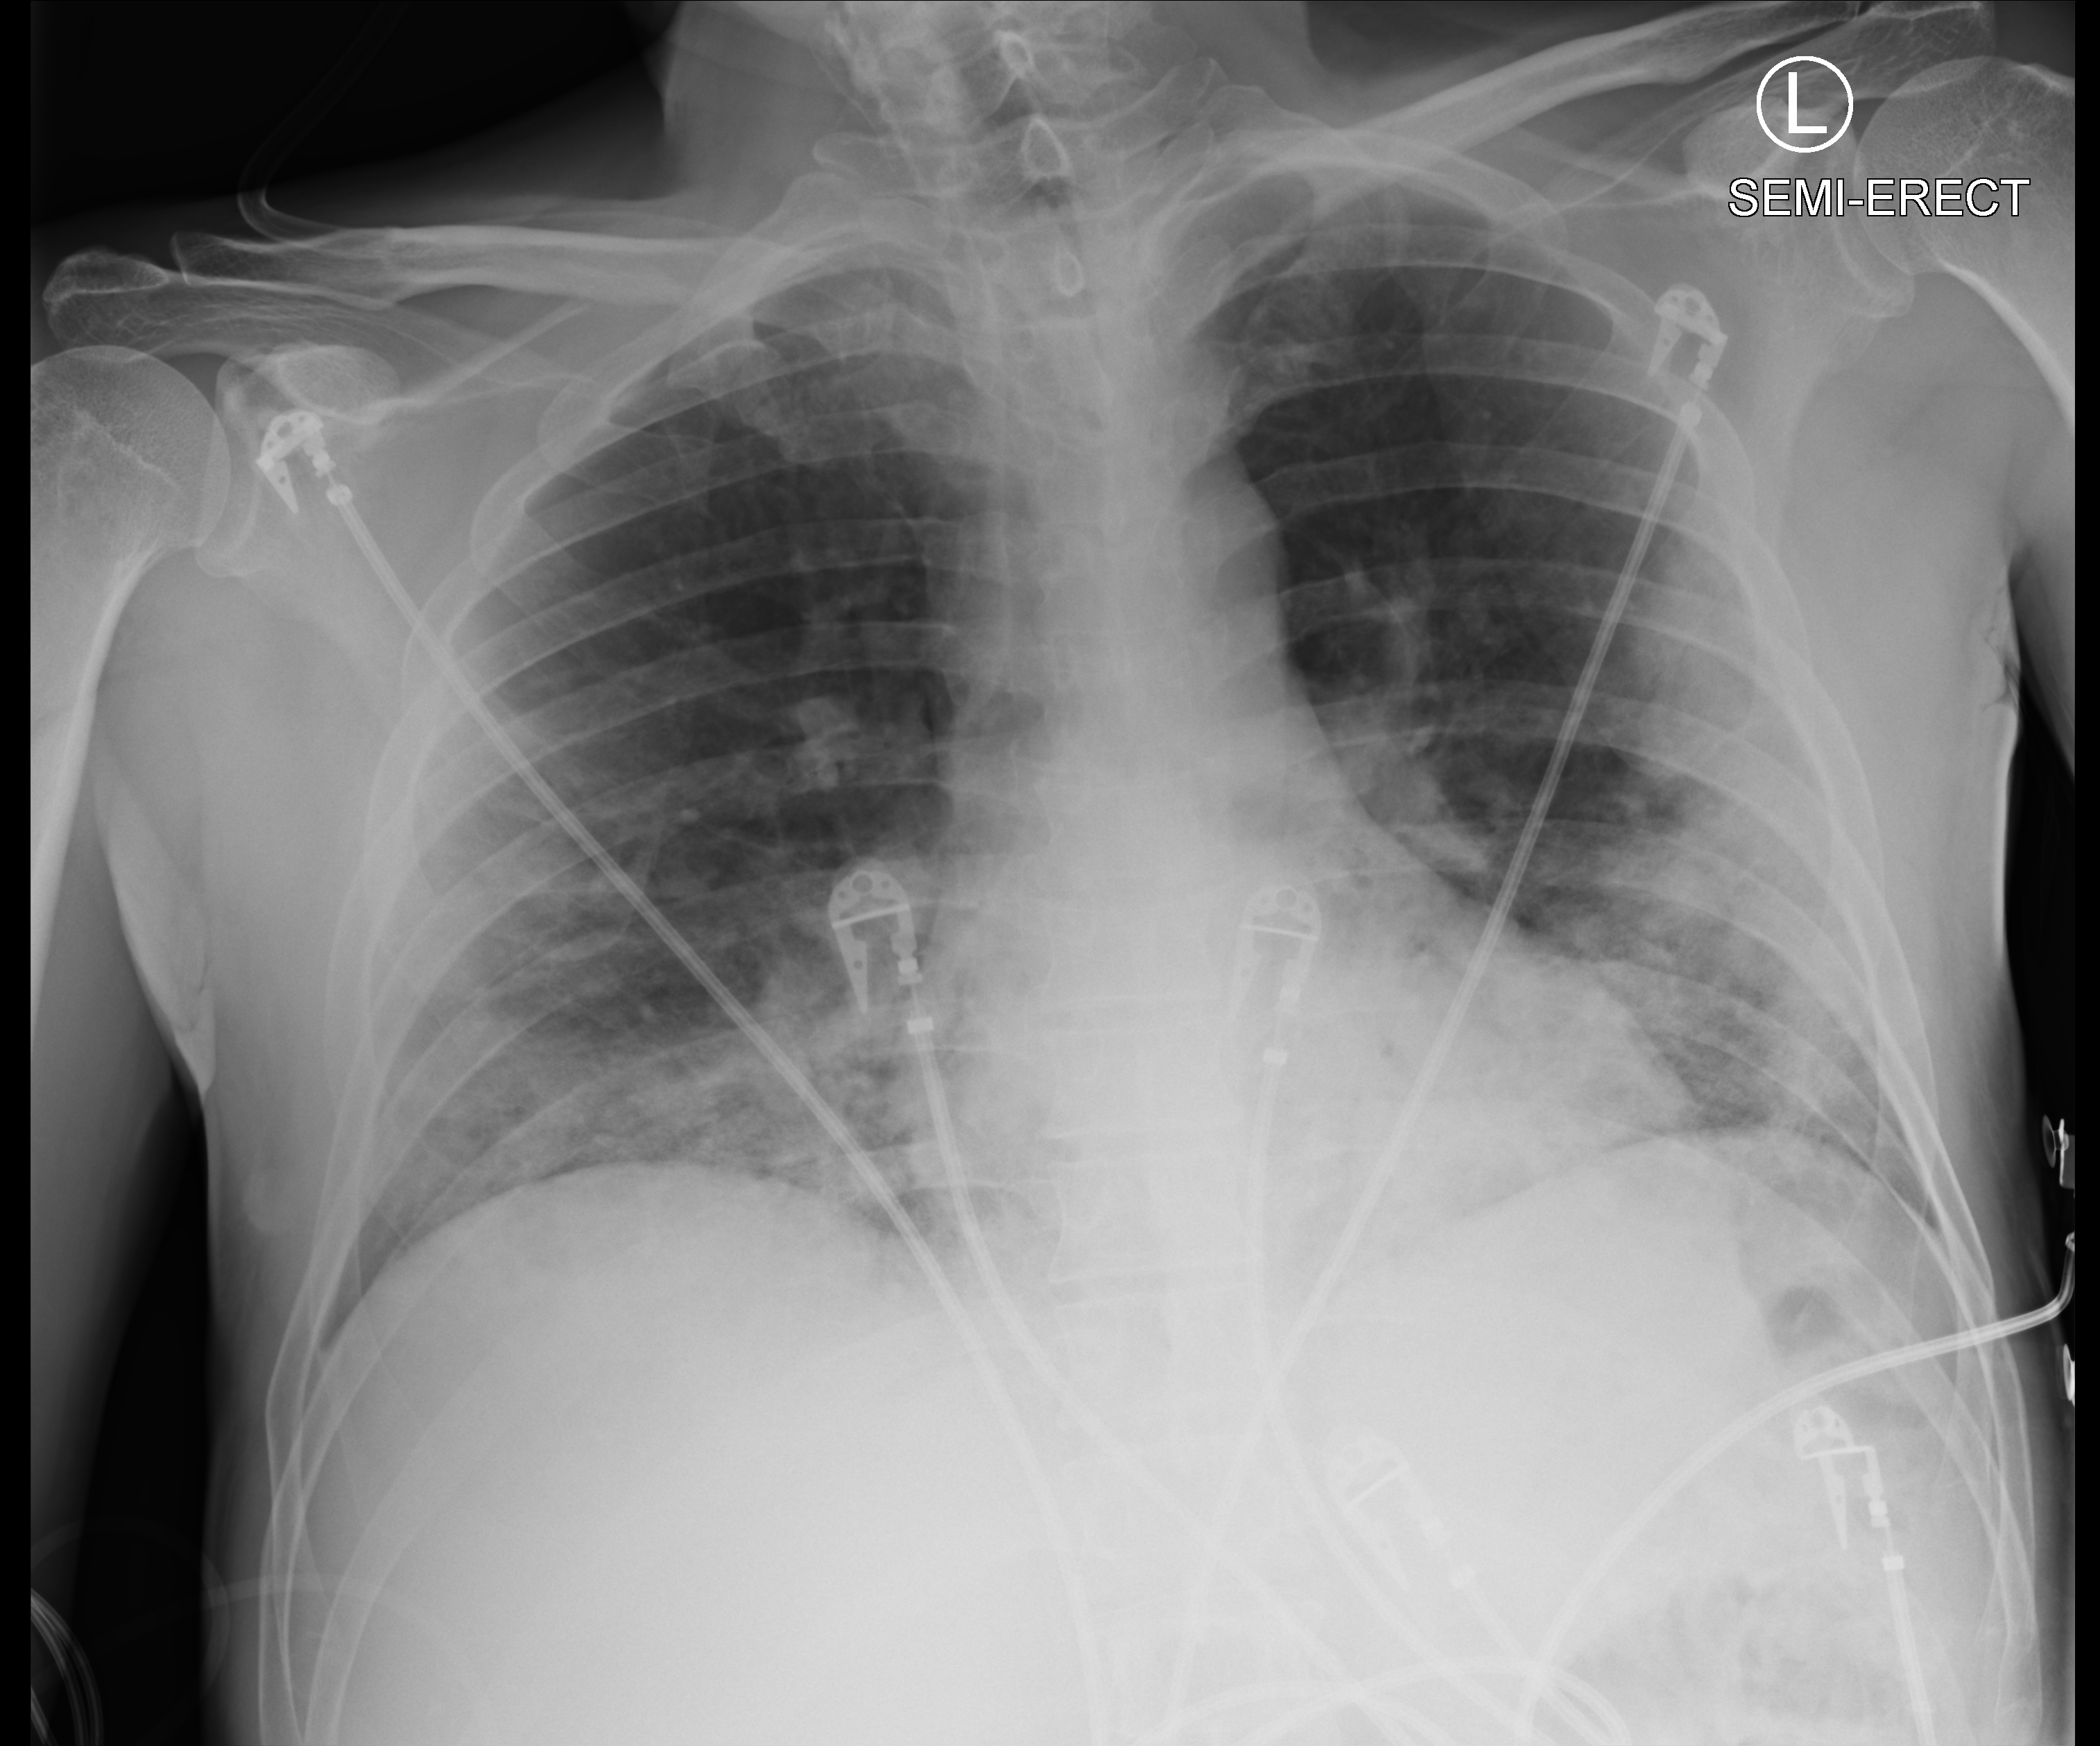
Frontal chest film.
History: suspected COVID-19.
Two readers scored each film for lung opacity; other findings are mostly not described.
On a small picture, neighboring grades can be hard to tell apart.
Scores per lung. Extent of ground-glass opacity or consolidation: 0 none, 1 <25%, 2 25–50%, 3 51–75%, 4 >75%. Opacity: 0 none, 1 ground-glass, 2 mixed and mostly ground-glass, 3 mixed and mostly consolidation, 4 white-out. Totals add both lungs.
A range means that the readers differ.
Right lung extent 1, opacity 1; left lung extent 2, opacity 2. Mean totals: extent 3 of 8, opacity 3 of 8.